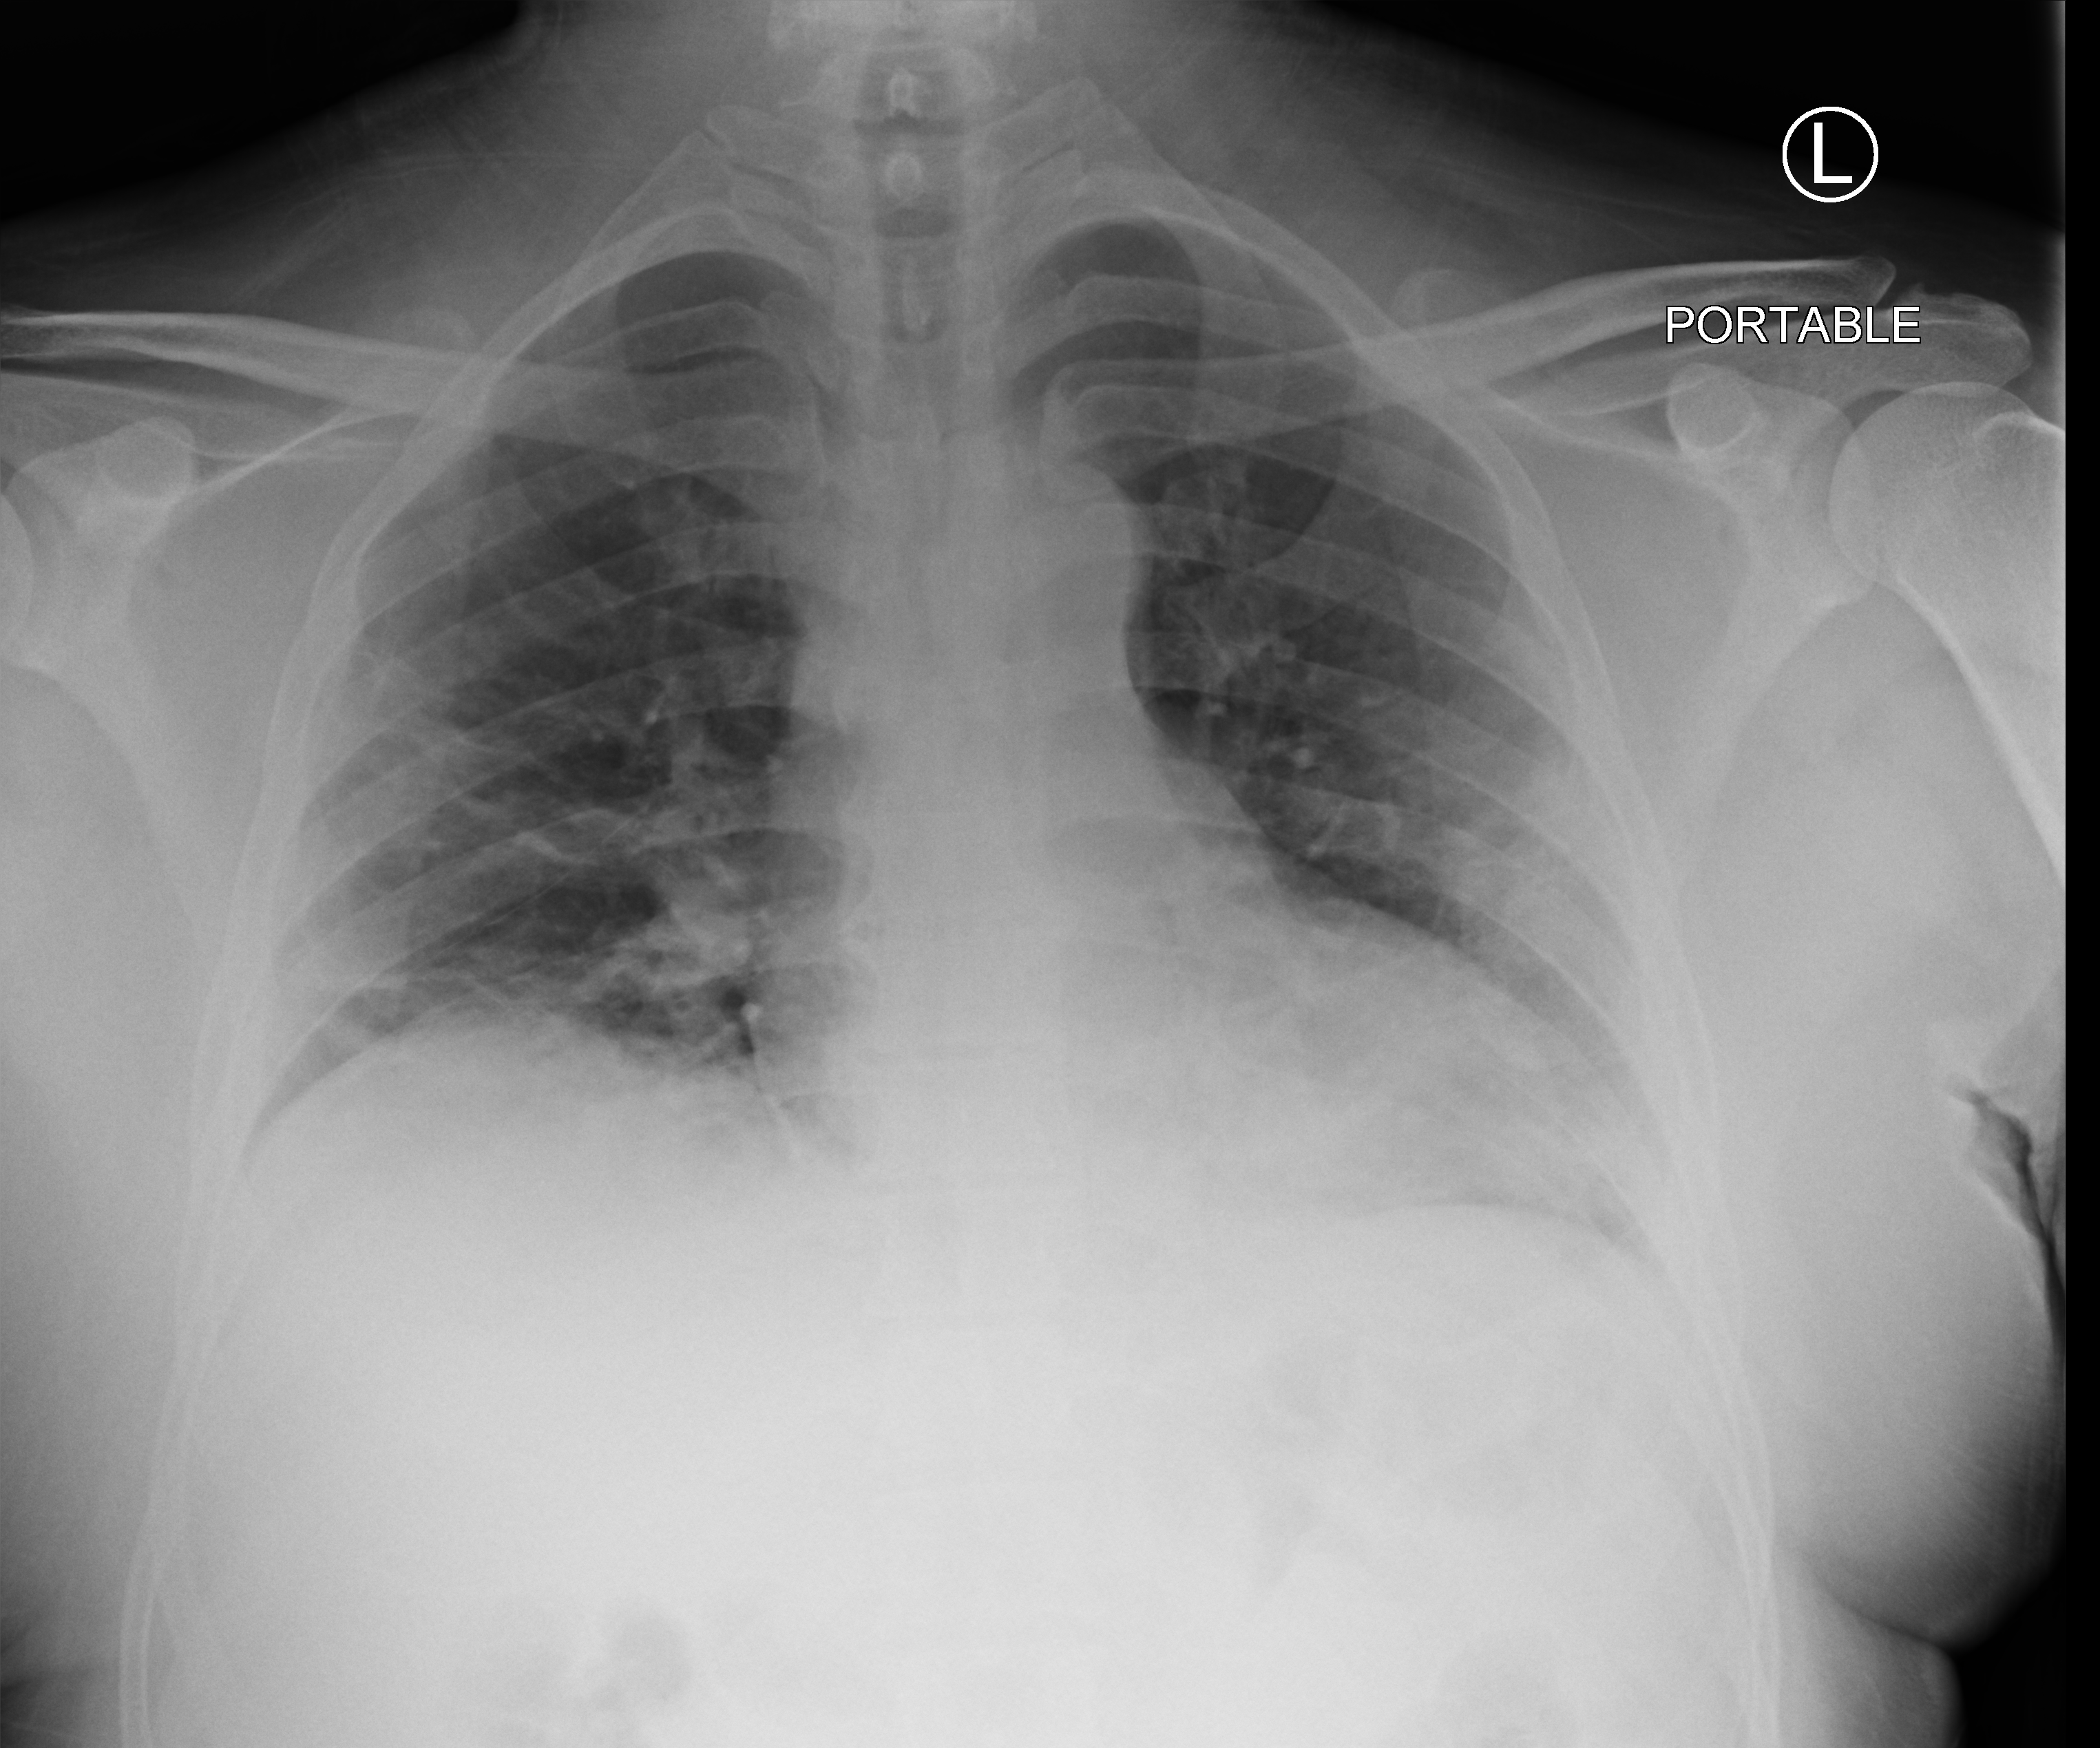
Chest X-ray, frontal view.
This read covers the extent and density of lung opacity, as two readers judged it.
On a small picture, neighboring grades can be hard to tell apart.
Right lung: mixed opacity, mostly ground-glass, involving 25–50%. Left lung: mixed opacity, mostly ground-glass, involving 25–50%.